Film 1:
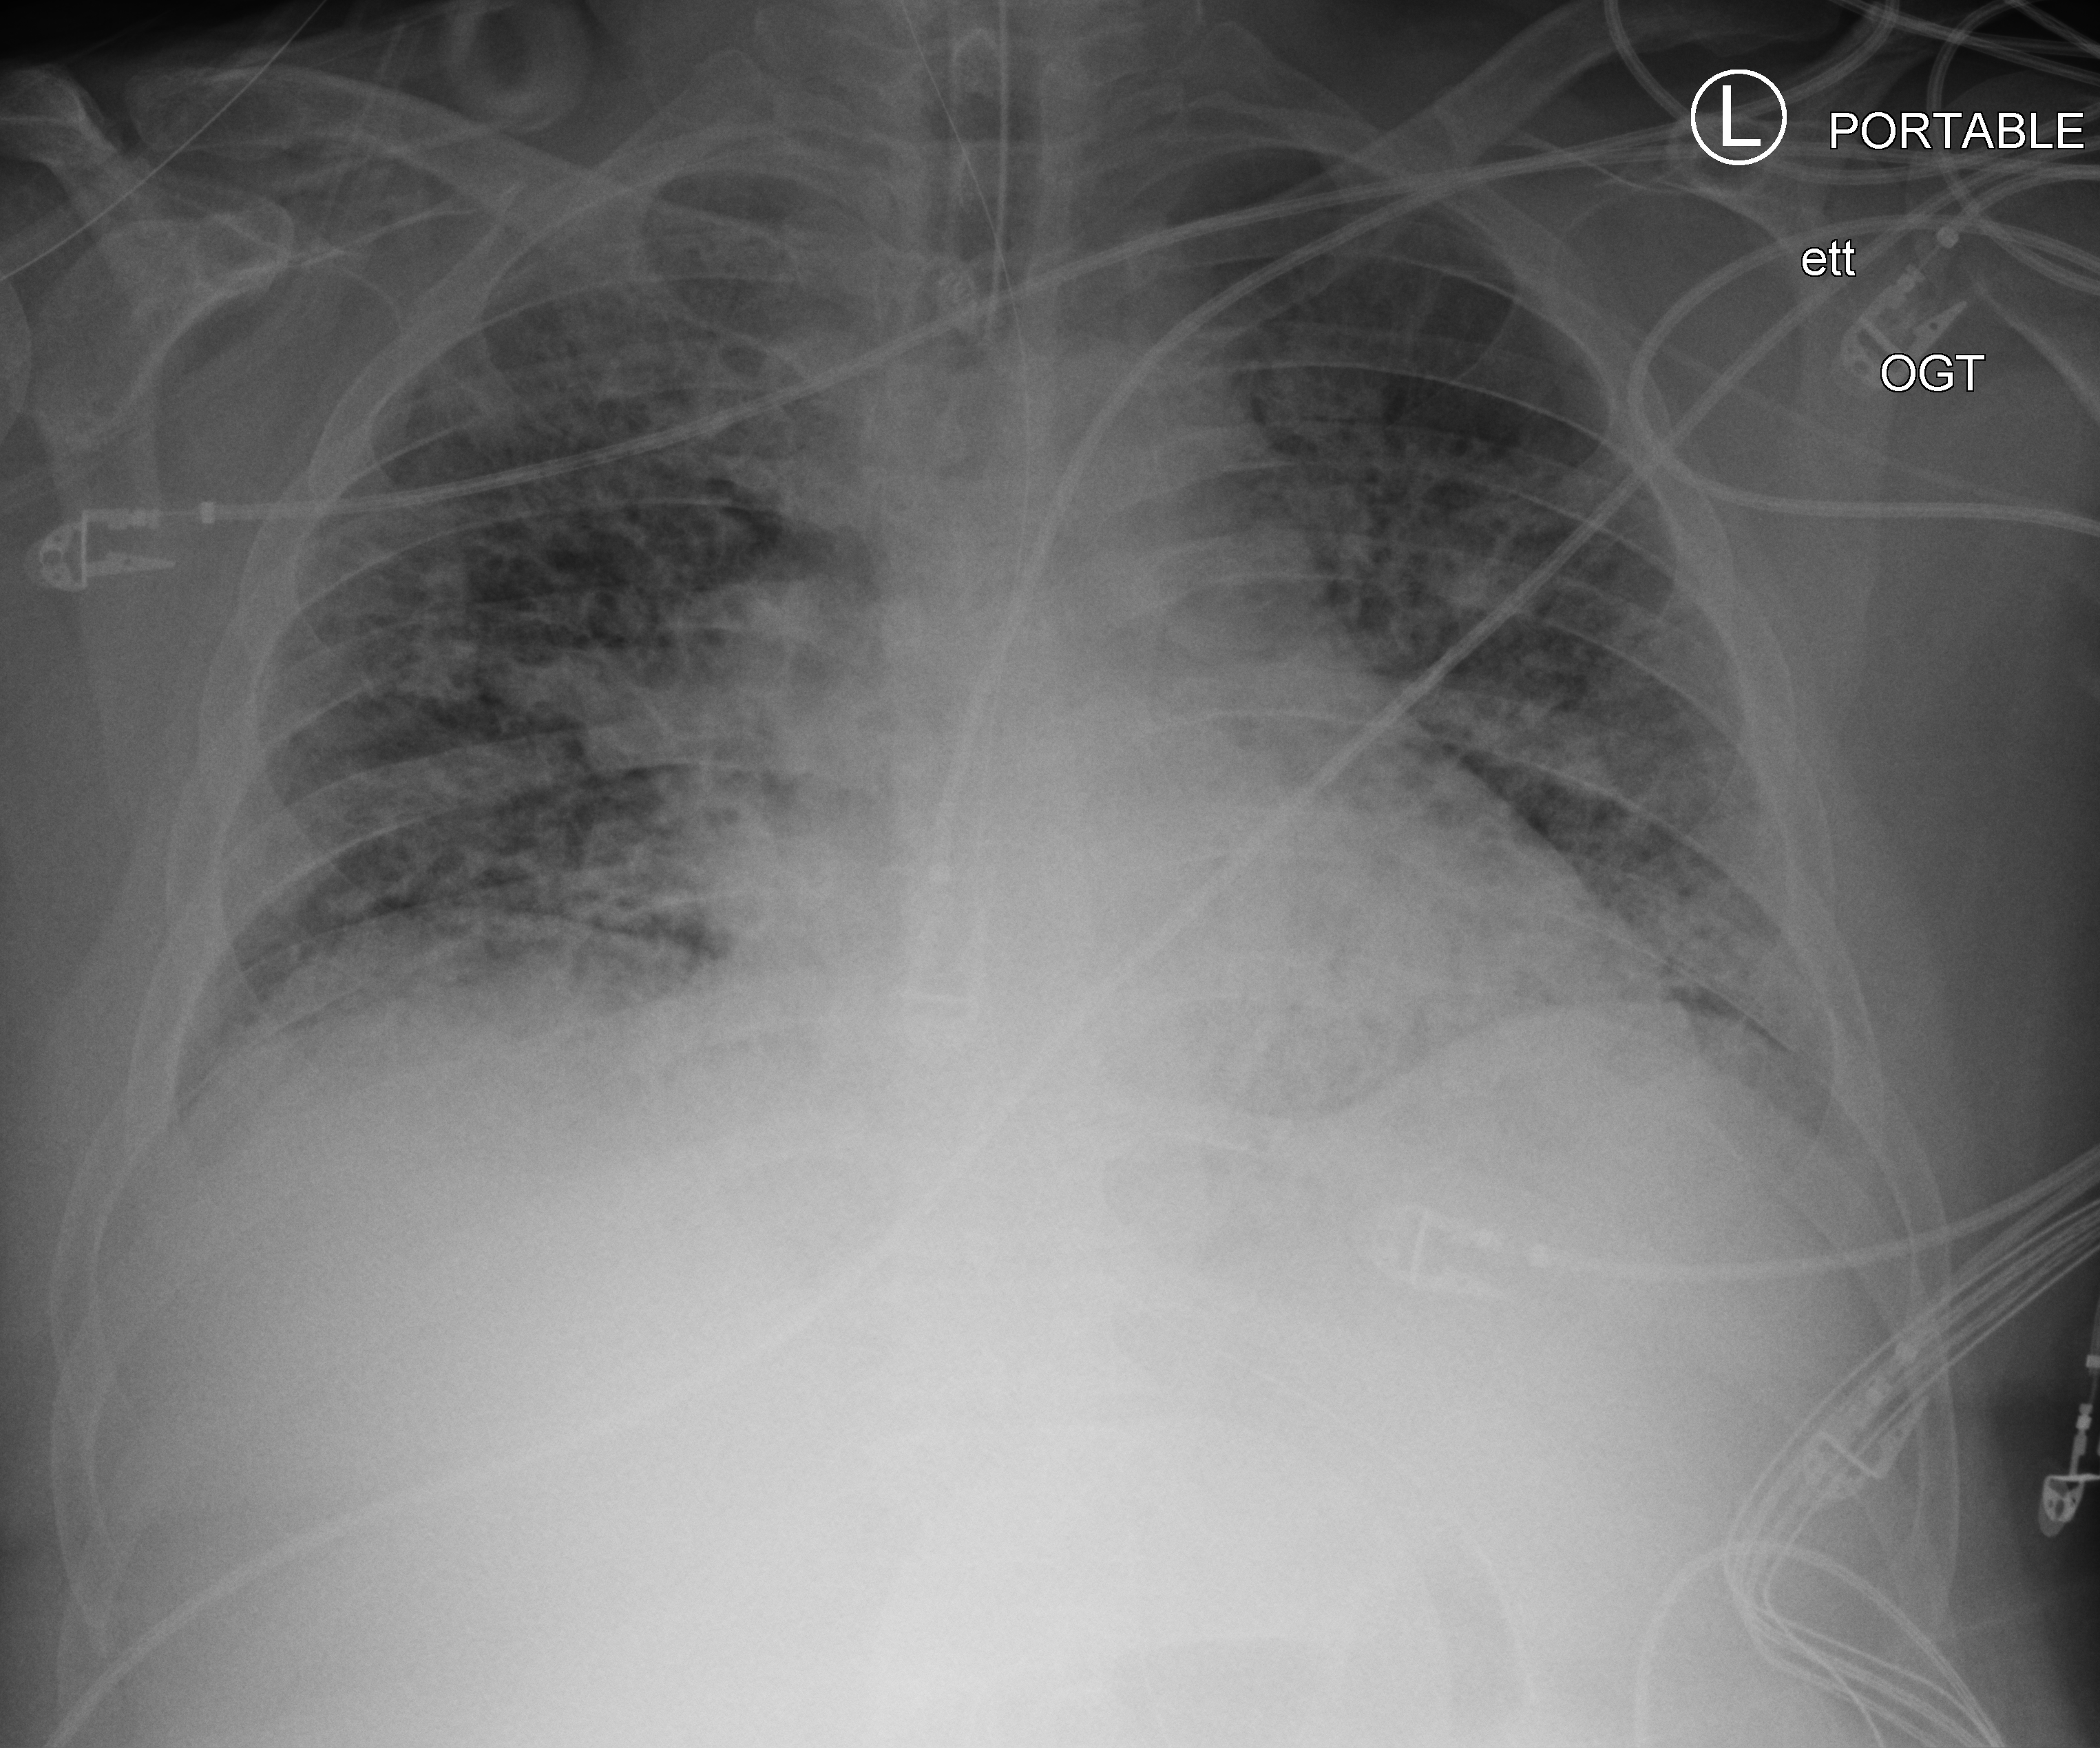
Frontal chest radiograph.
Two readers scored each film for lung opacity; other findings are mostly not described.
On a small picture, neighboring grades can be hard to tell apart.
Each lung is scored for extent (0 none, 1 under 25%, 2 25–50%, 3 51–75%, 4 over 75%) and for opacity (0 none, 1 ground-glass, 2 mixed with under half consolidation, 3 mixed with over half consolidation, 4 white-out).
{"reads": [{"right_extent": 4, "right_opacity": 2, "left_extent": 4, "left_opacity": 2}, {"right_extent": 4, "right_opacity": 2, "left_extent": 4, "left_opacity": 2}]}
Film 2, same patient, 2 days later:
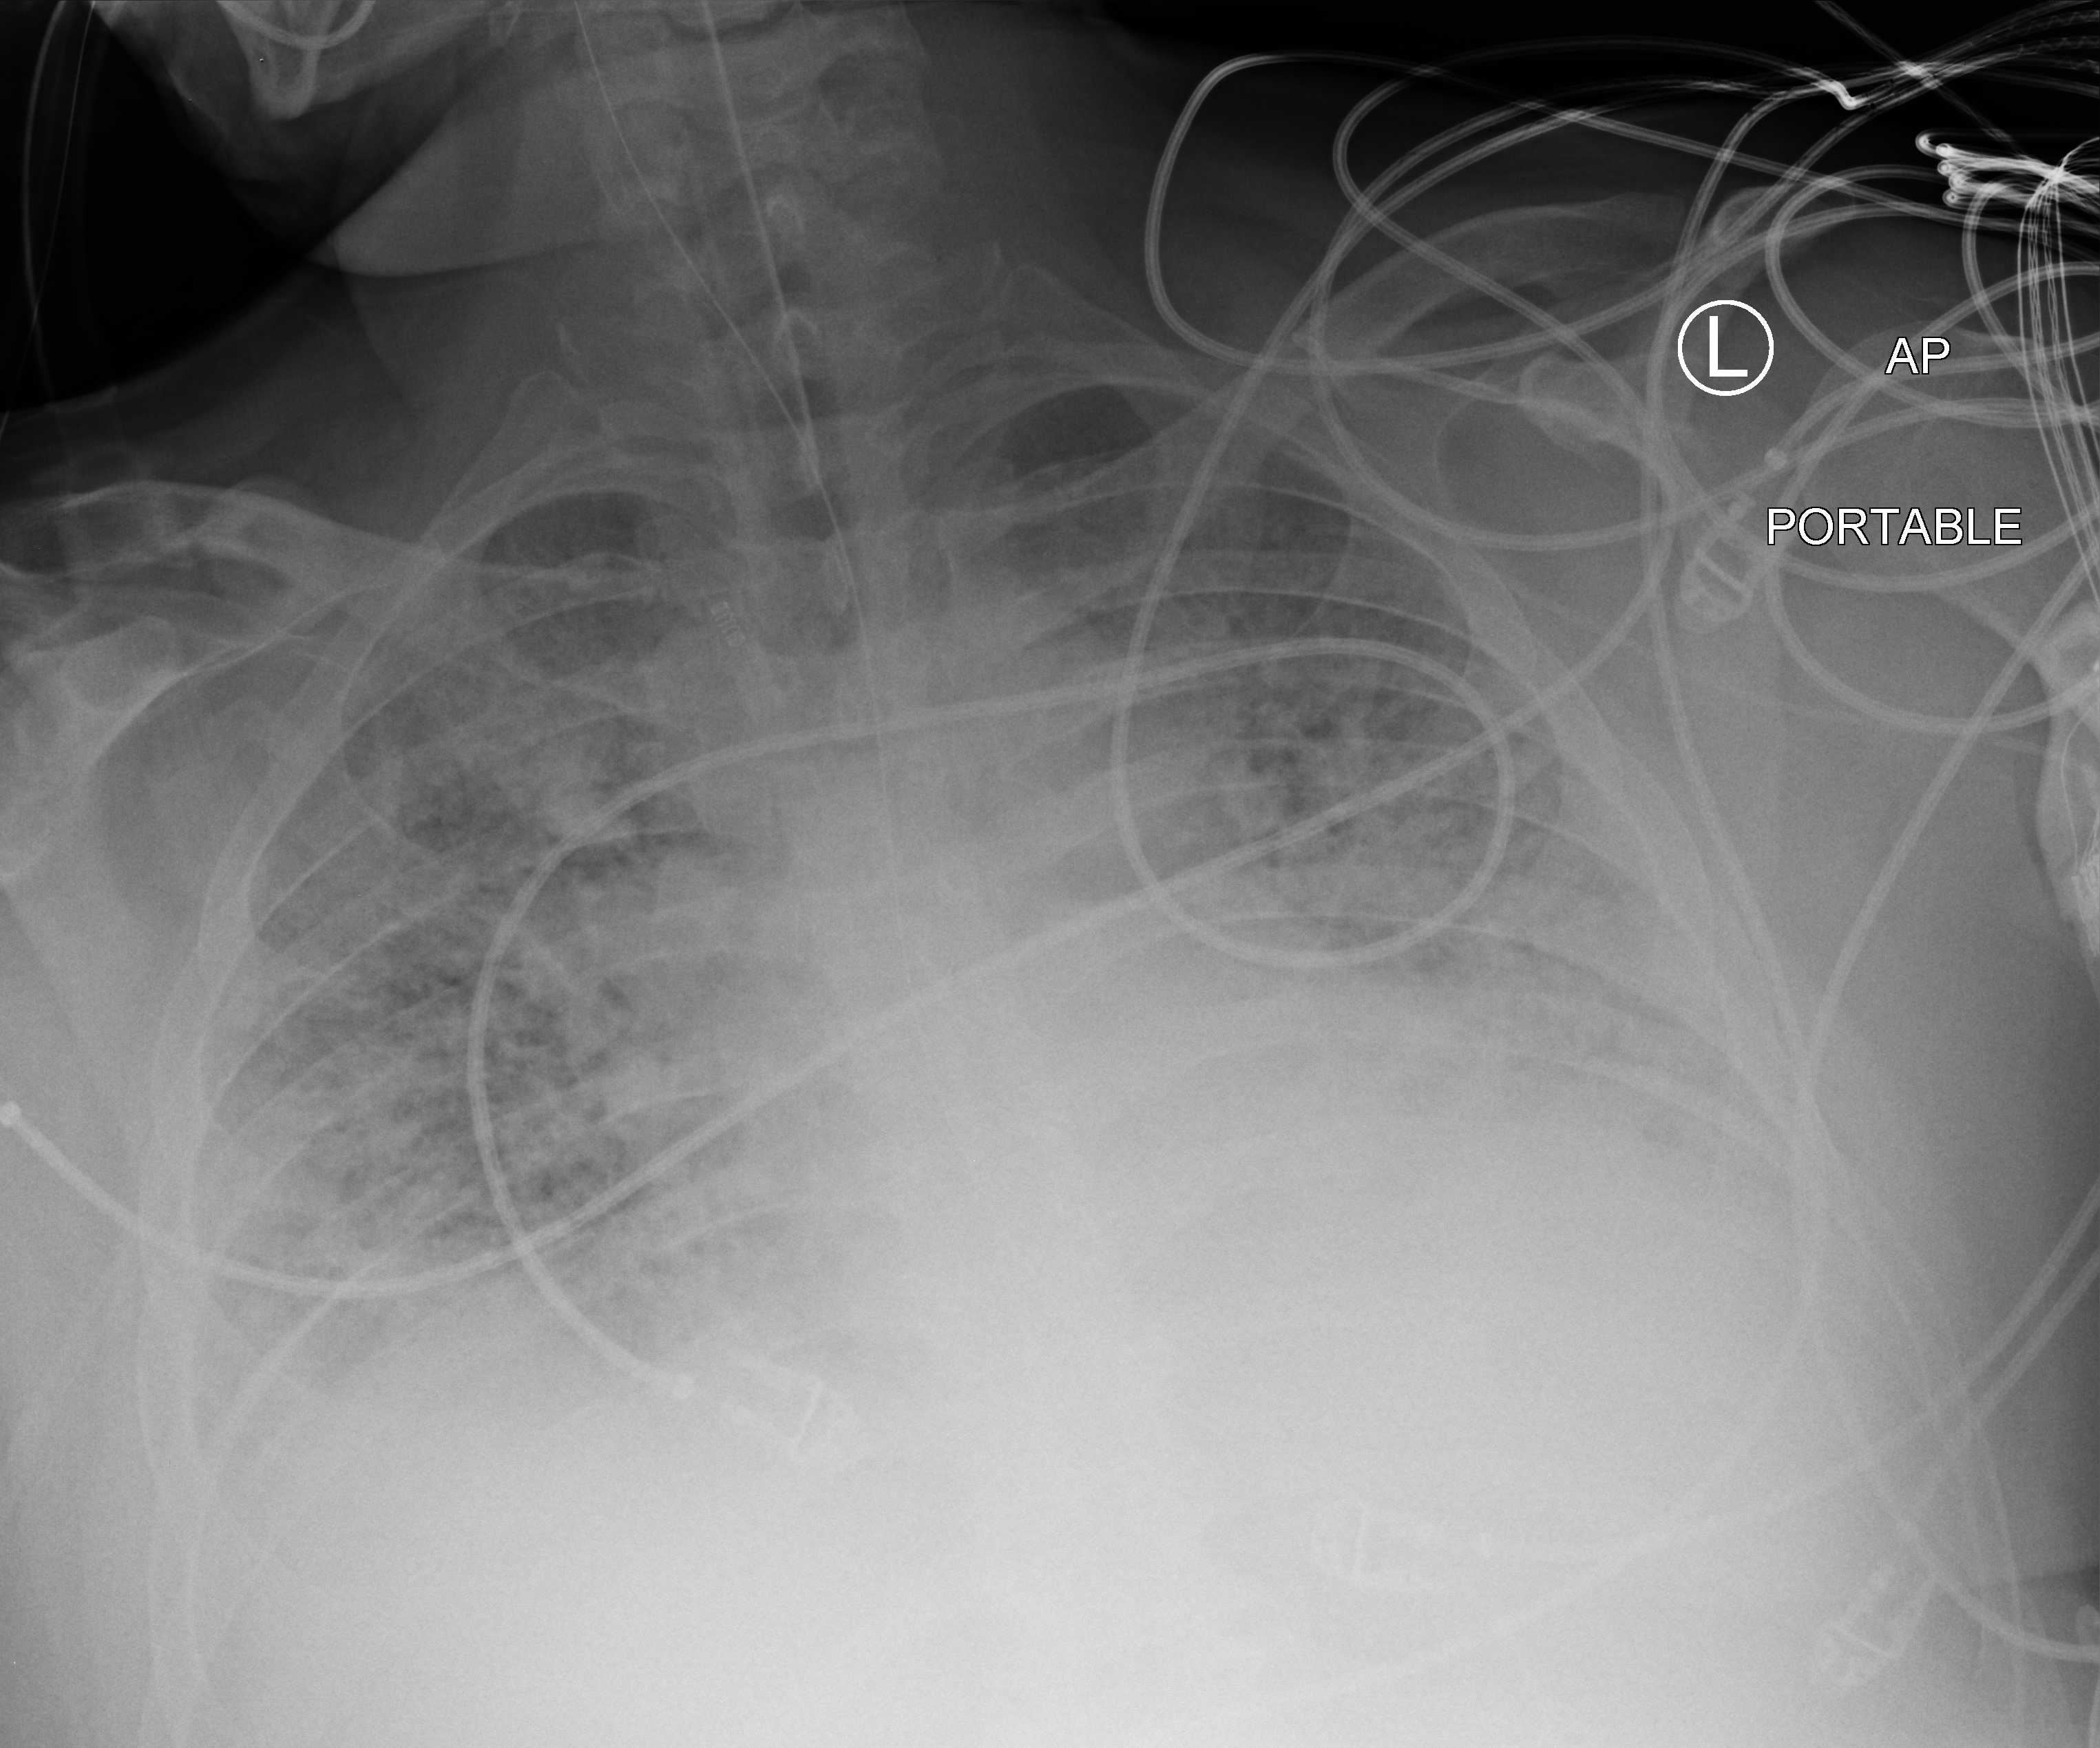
{"reads": [{"right_extent": 4, "right_opacity": 3, "left_extent": 4, "left_opacity": 3}, {"right_extent": 4, "right_opacity": 3, "left_extent": 4, "left_opacity": 3}]}
The first and last films have the same mean total extent, 8 of 8.